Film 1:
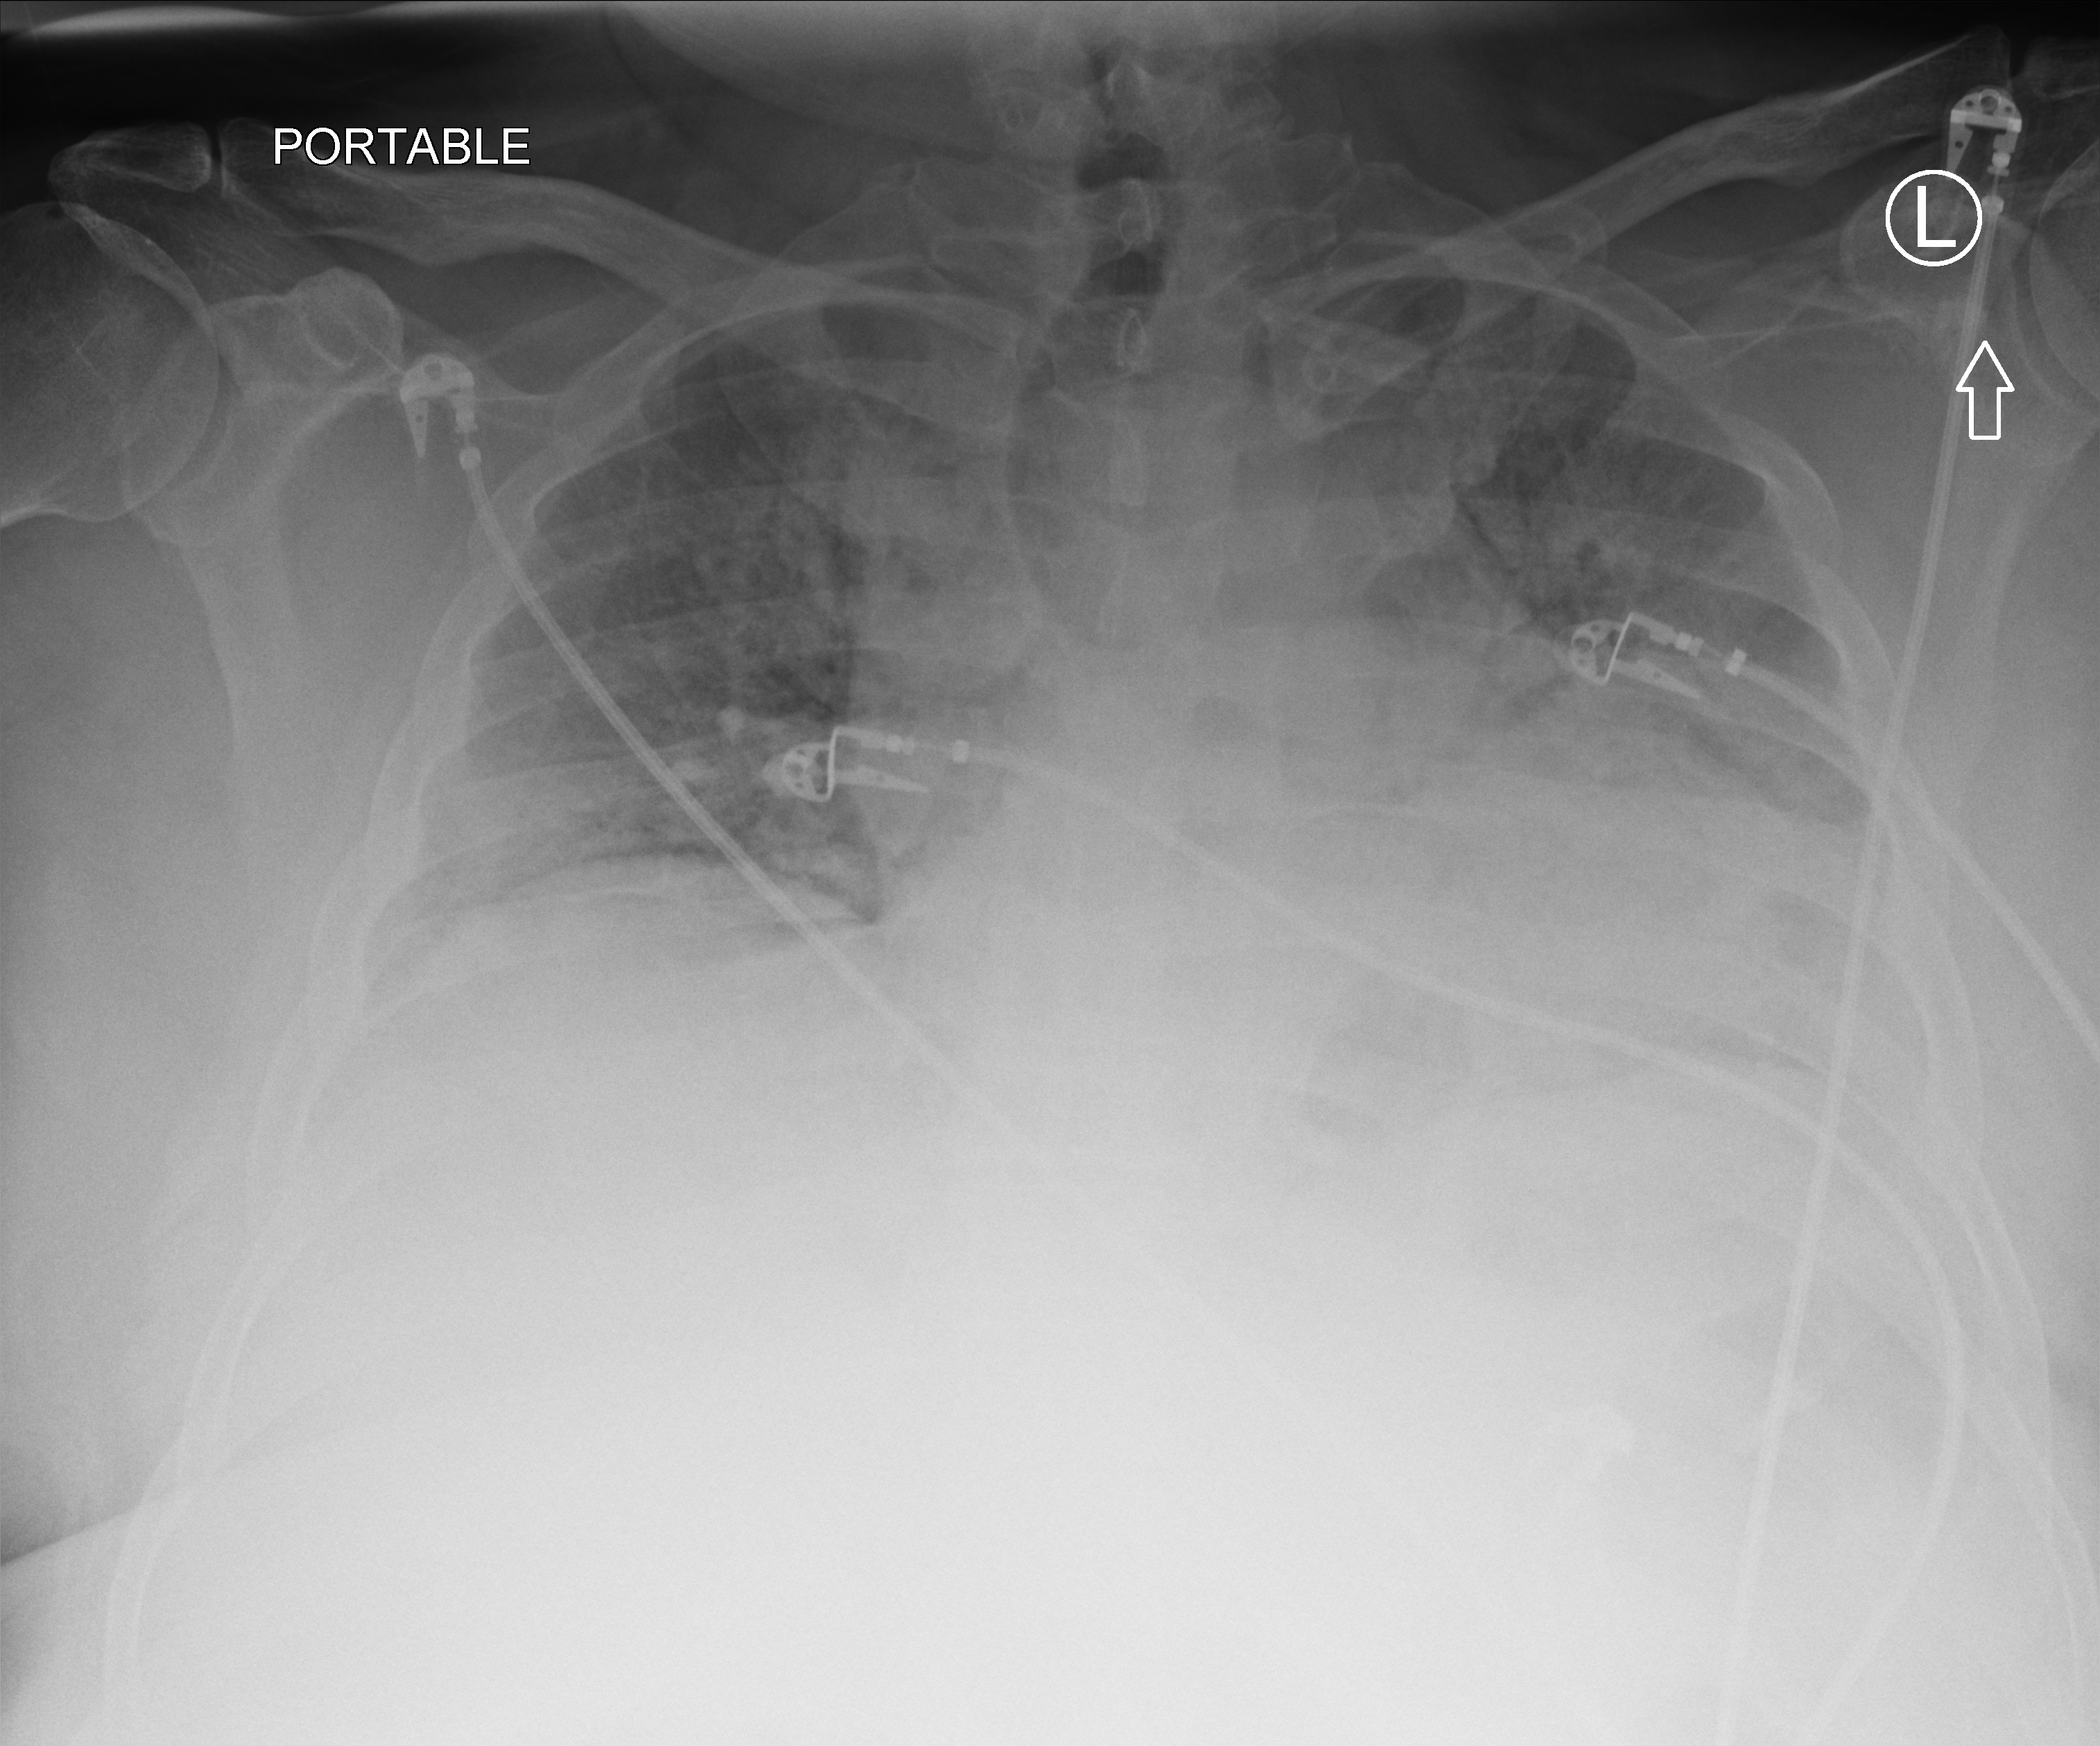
Frontal chest radiograph.
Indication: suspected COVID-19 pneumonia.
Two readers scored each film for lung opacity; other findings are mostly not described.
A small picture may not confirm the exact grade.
Right lung: mixed opacity, mostly ground-glass, involving over 75%. Left lung: mixed opacity, mostly consolidation, involving over 75%.
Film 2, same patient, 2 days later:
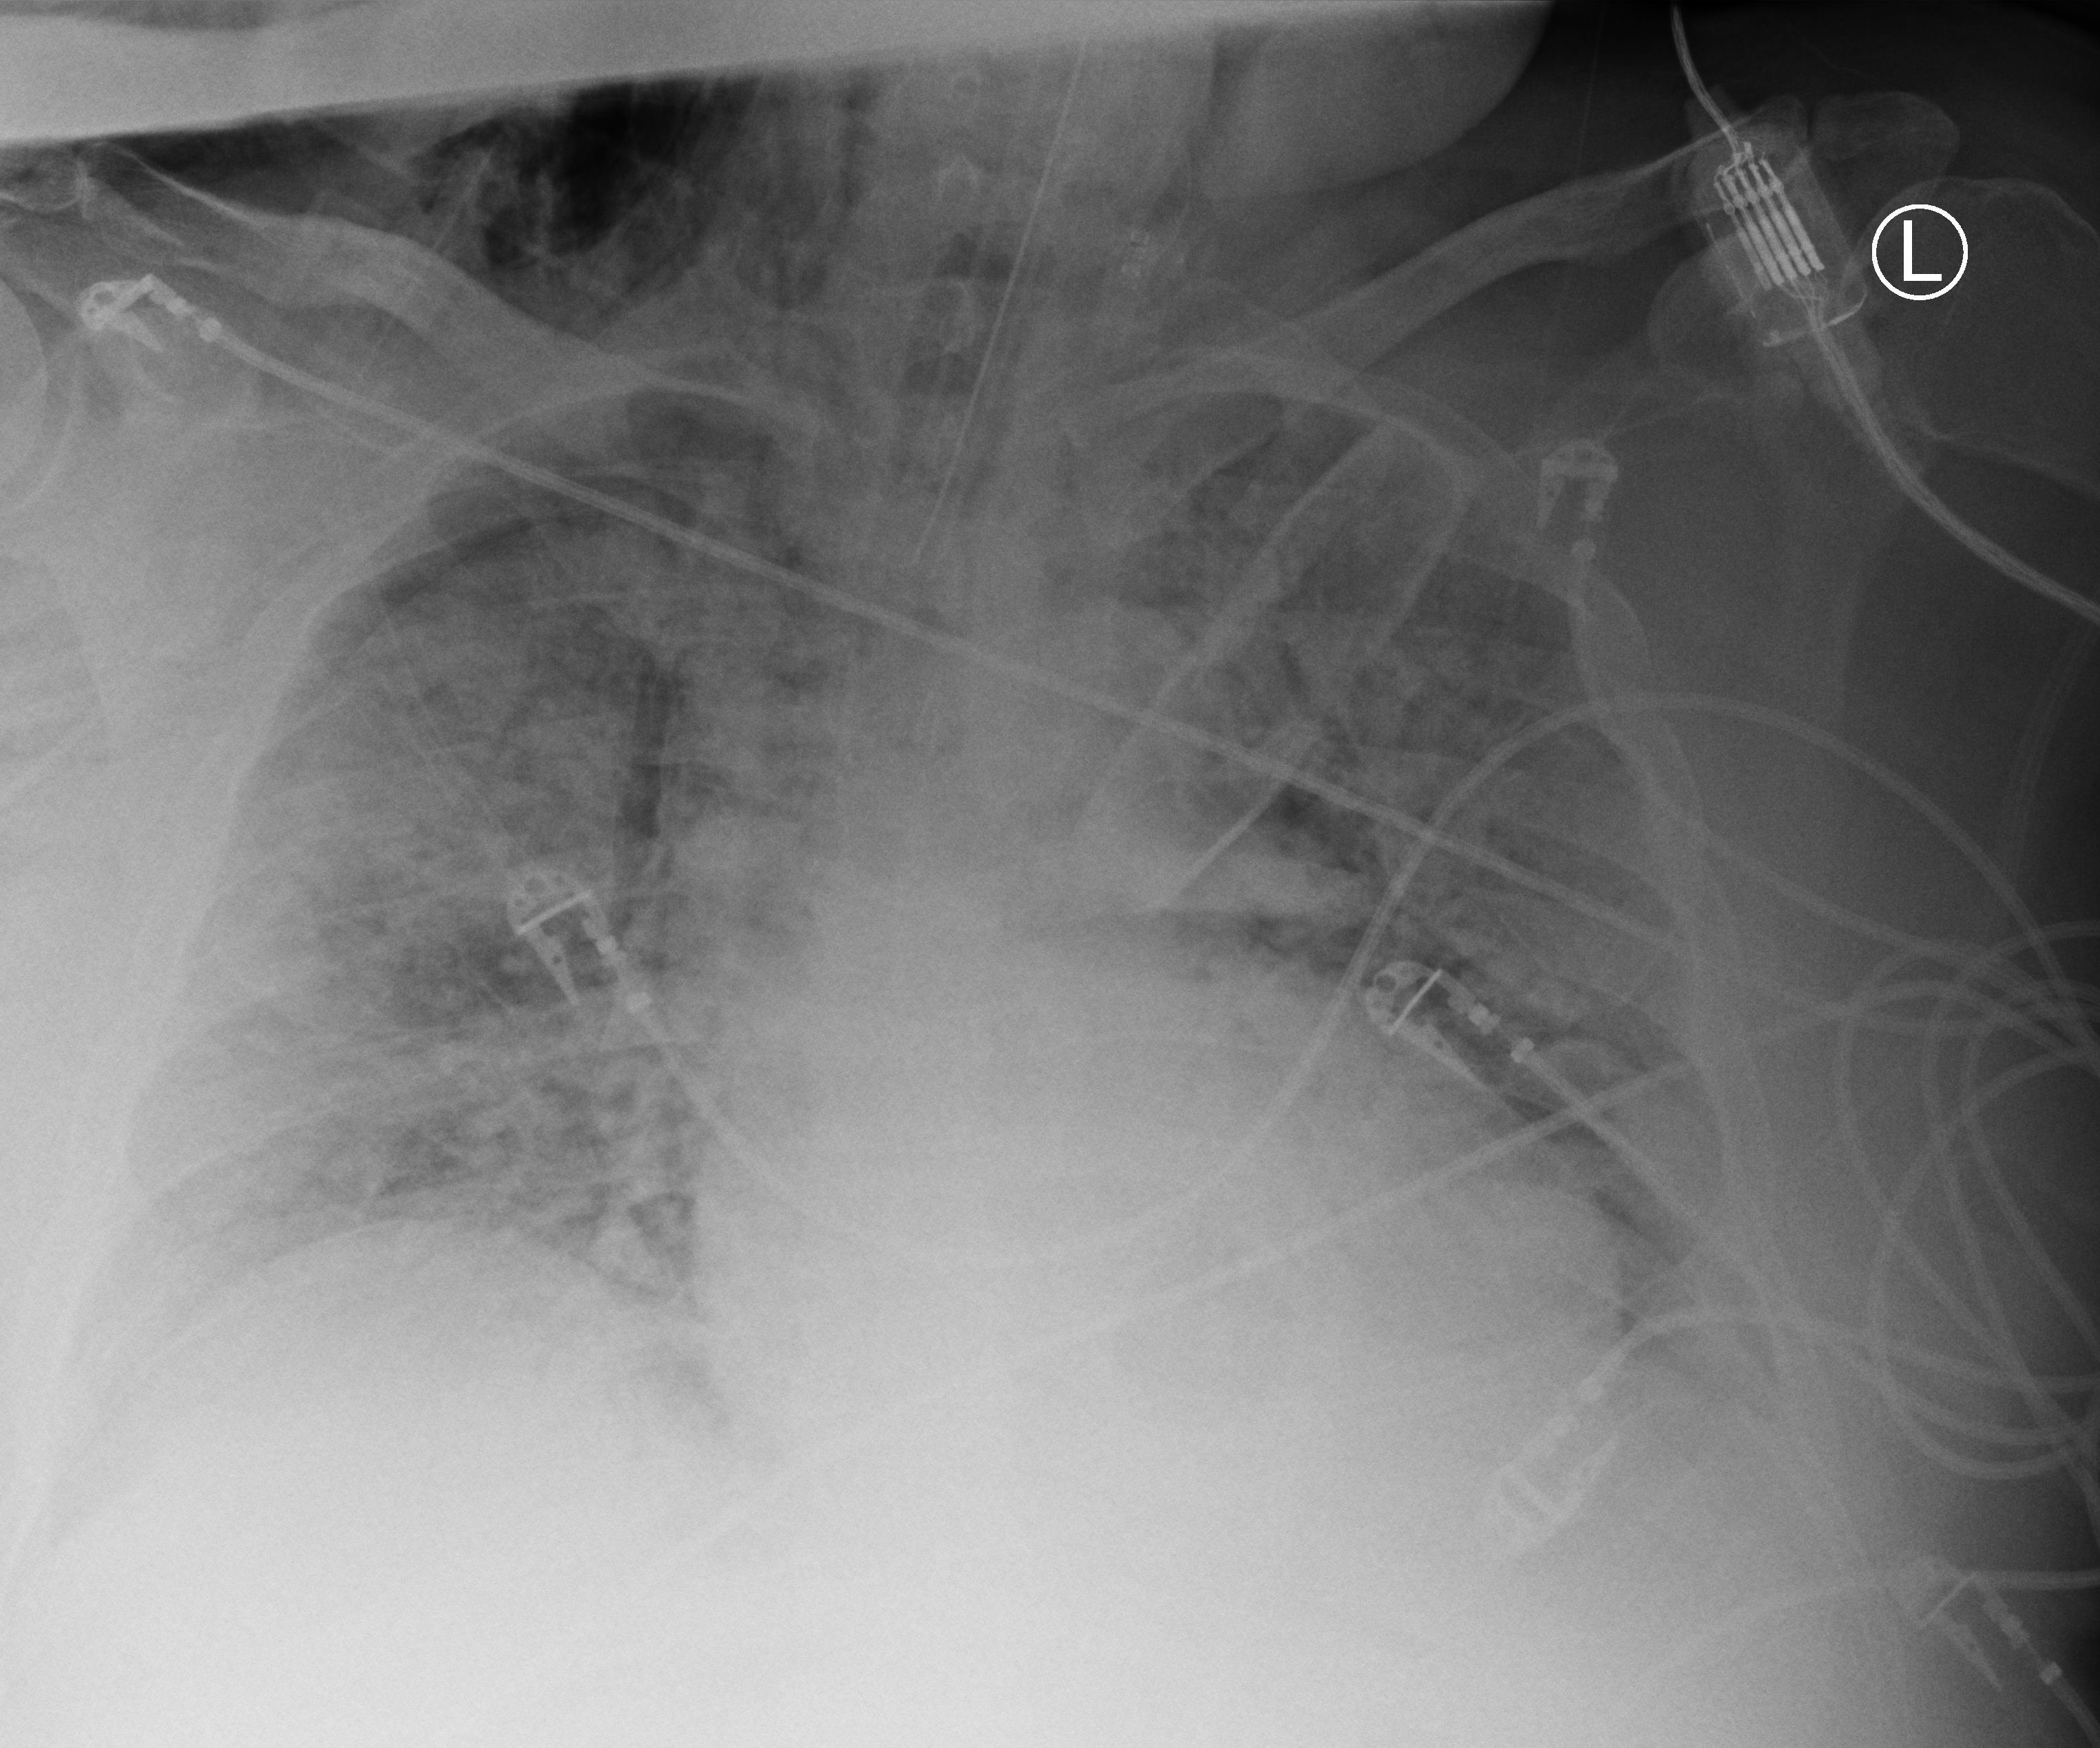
Right lung: the densest grade of opacity (grade 4, white-out), involving over 75%. Left lung: the densest grade of opacity (grade 4, white-out), involving over 75%.
The first and last films have the same mean total extent, 8 of 8.